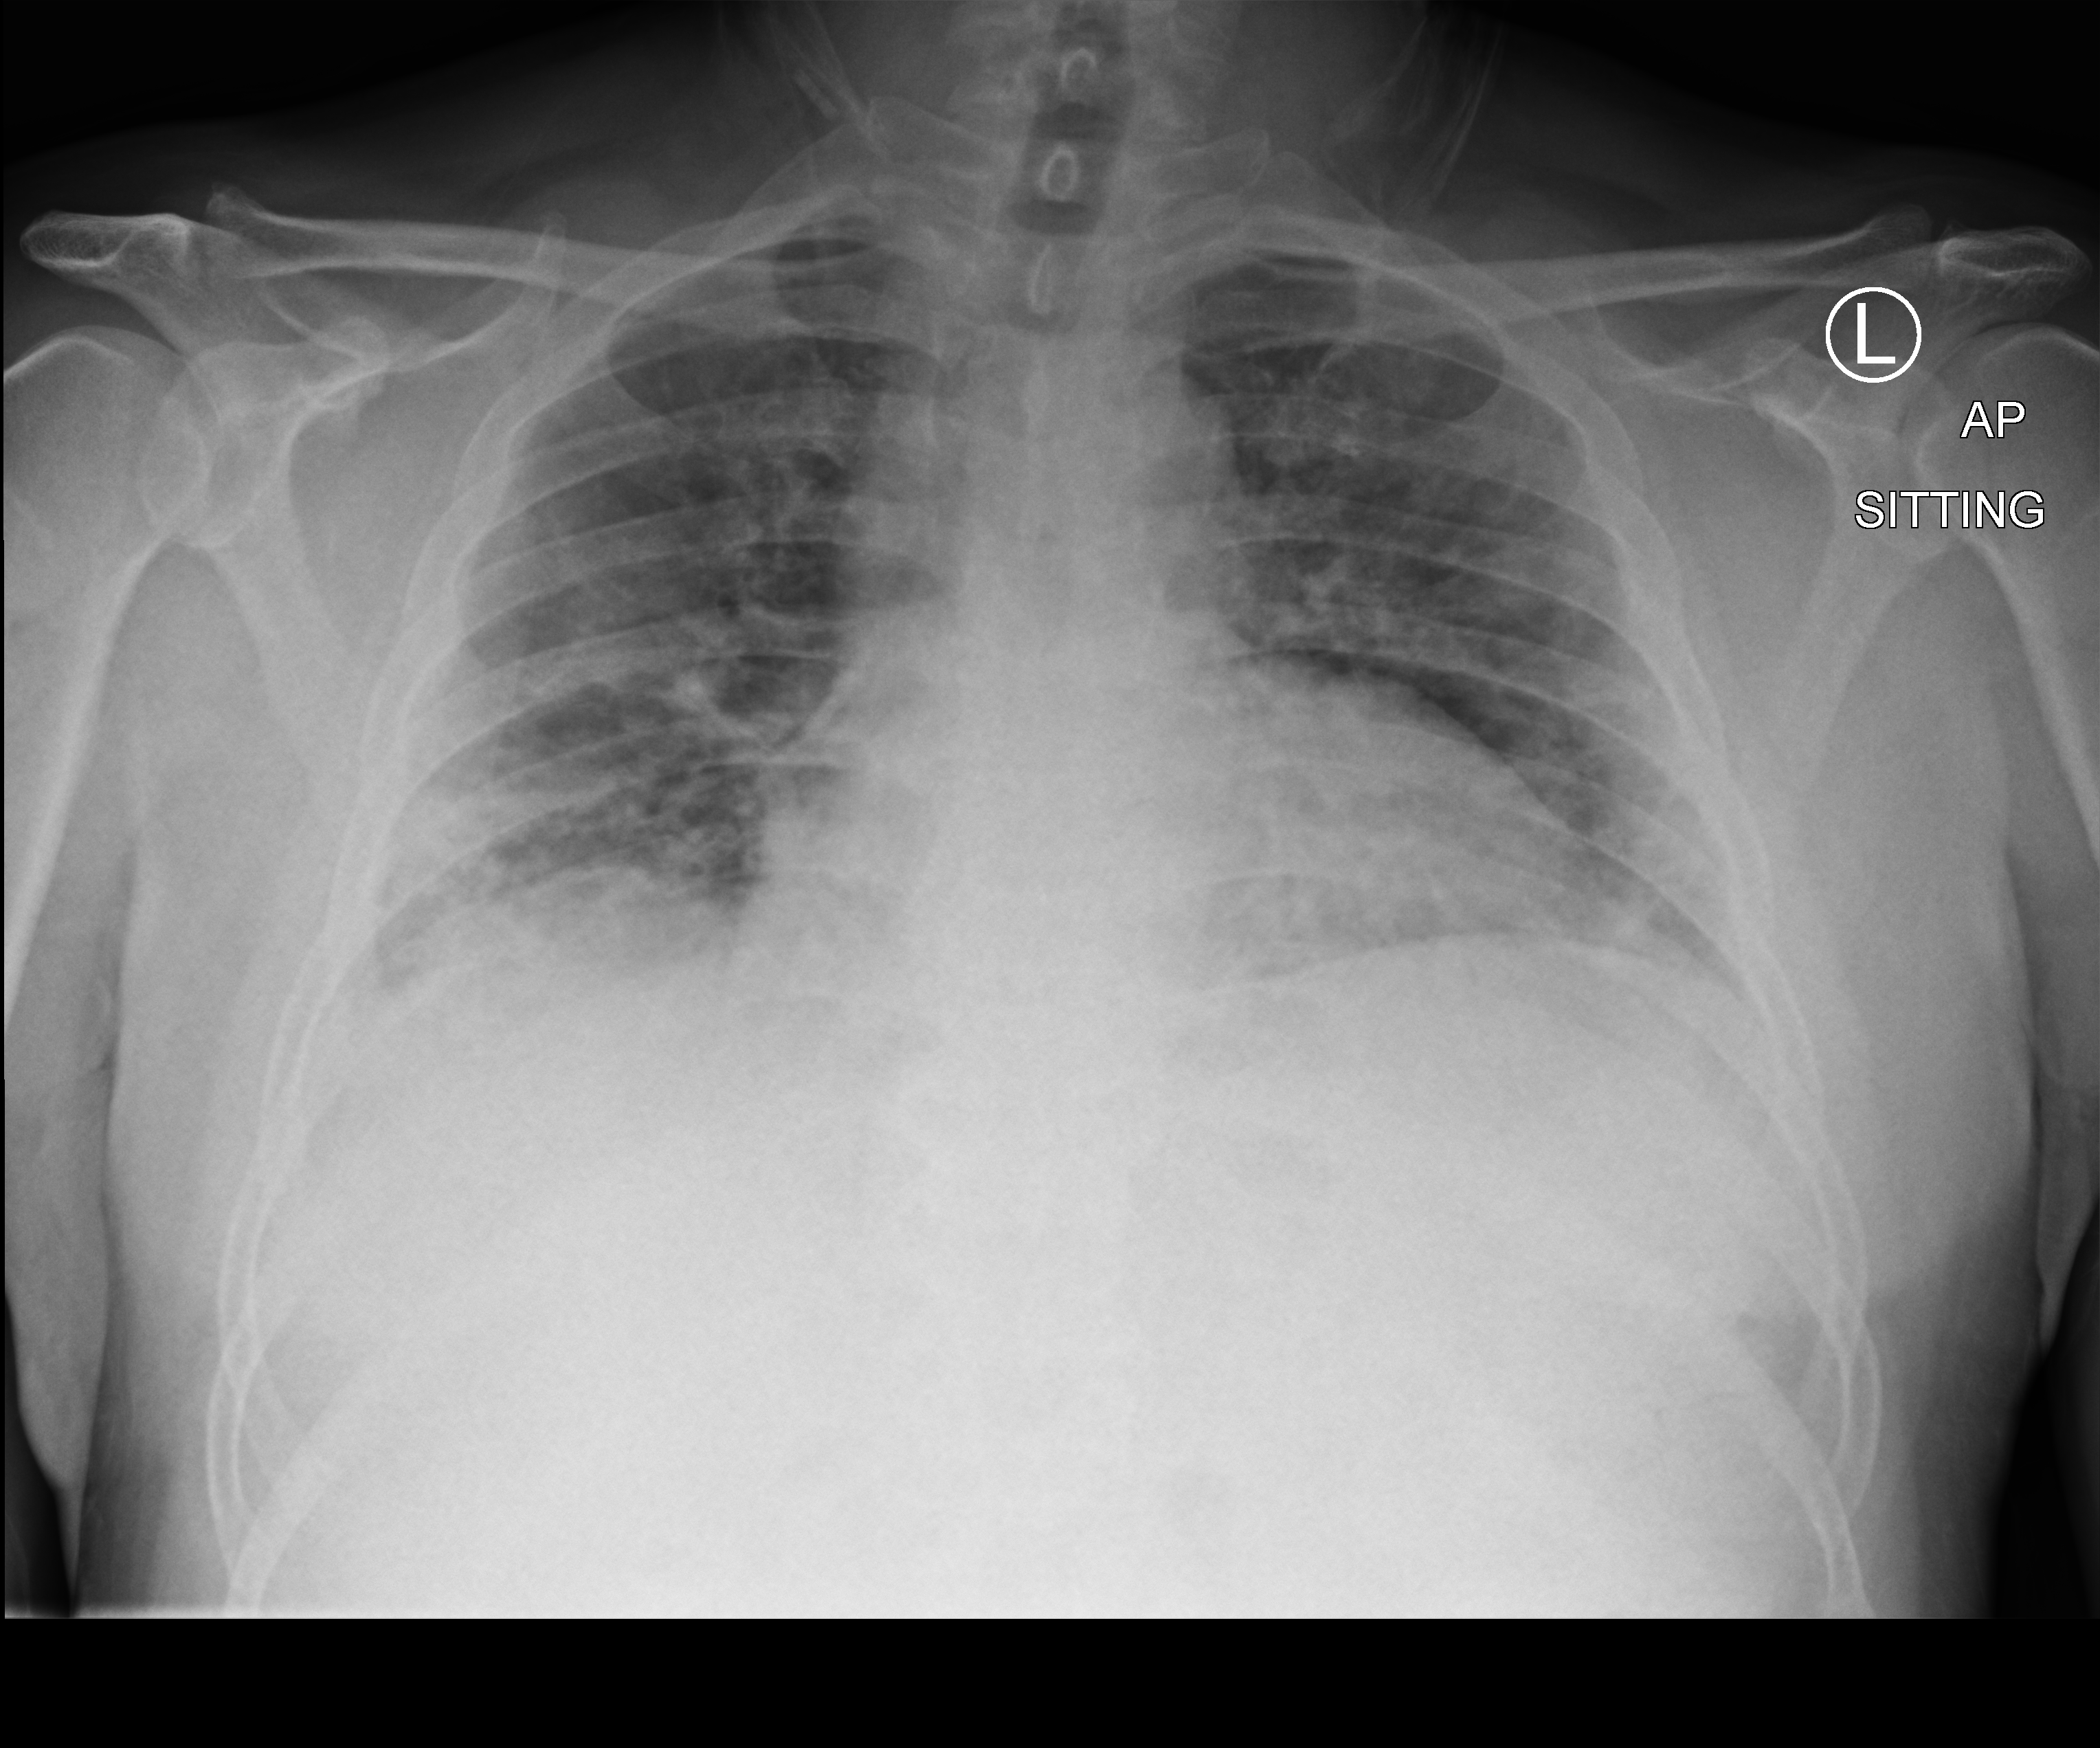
Chest X-ray, frontal view.
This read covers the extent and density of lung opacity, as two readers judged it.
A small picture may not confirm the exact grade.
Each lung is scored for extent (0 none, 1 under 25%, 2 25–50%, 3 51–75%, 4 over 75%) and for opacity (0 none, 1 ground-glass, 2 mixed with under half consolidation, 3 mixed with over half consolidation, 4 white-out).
Reader 1: extent right 3, left 3 (total 6); opacity right 2, left 2 (total 4).
Reader 2: extent right 2, left 3 (total 5); opacity right 2, left 2 (total 4).